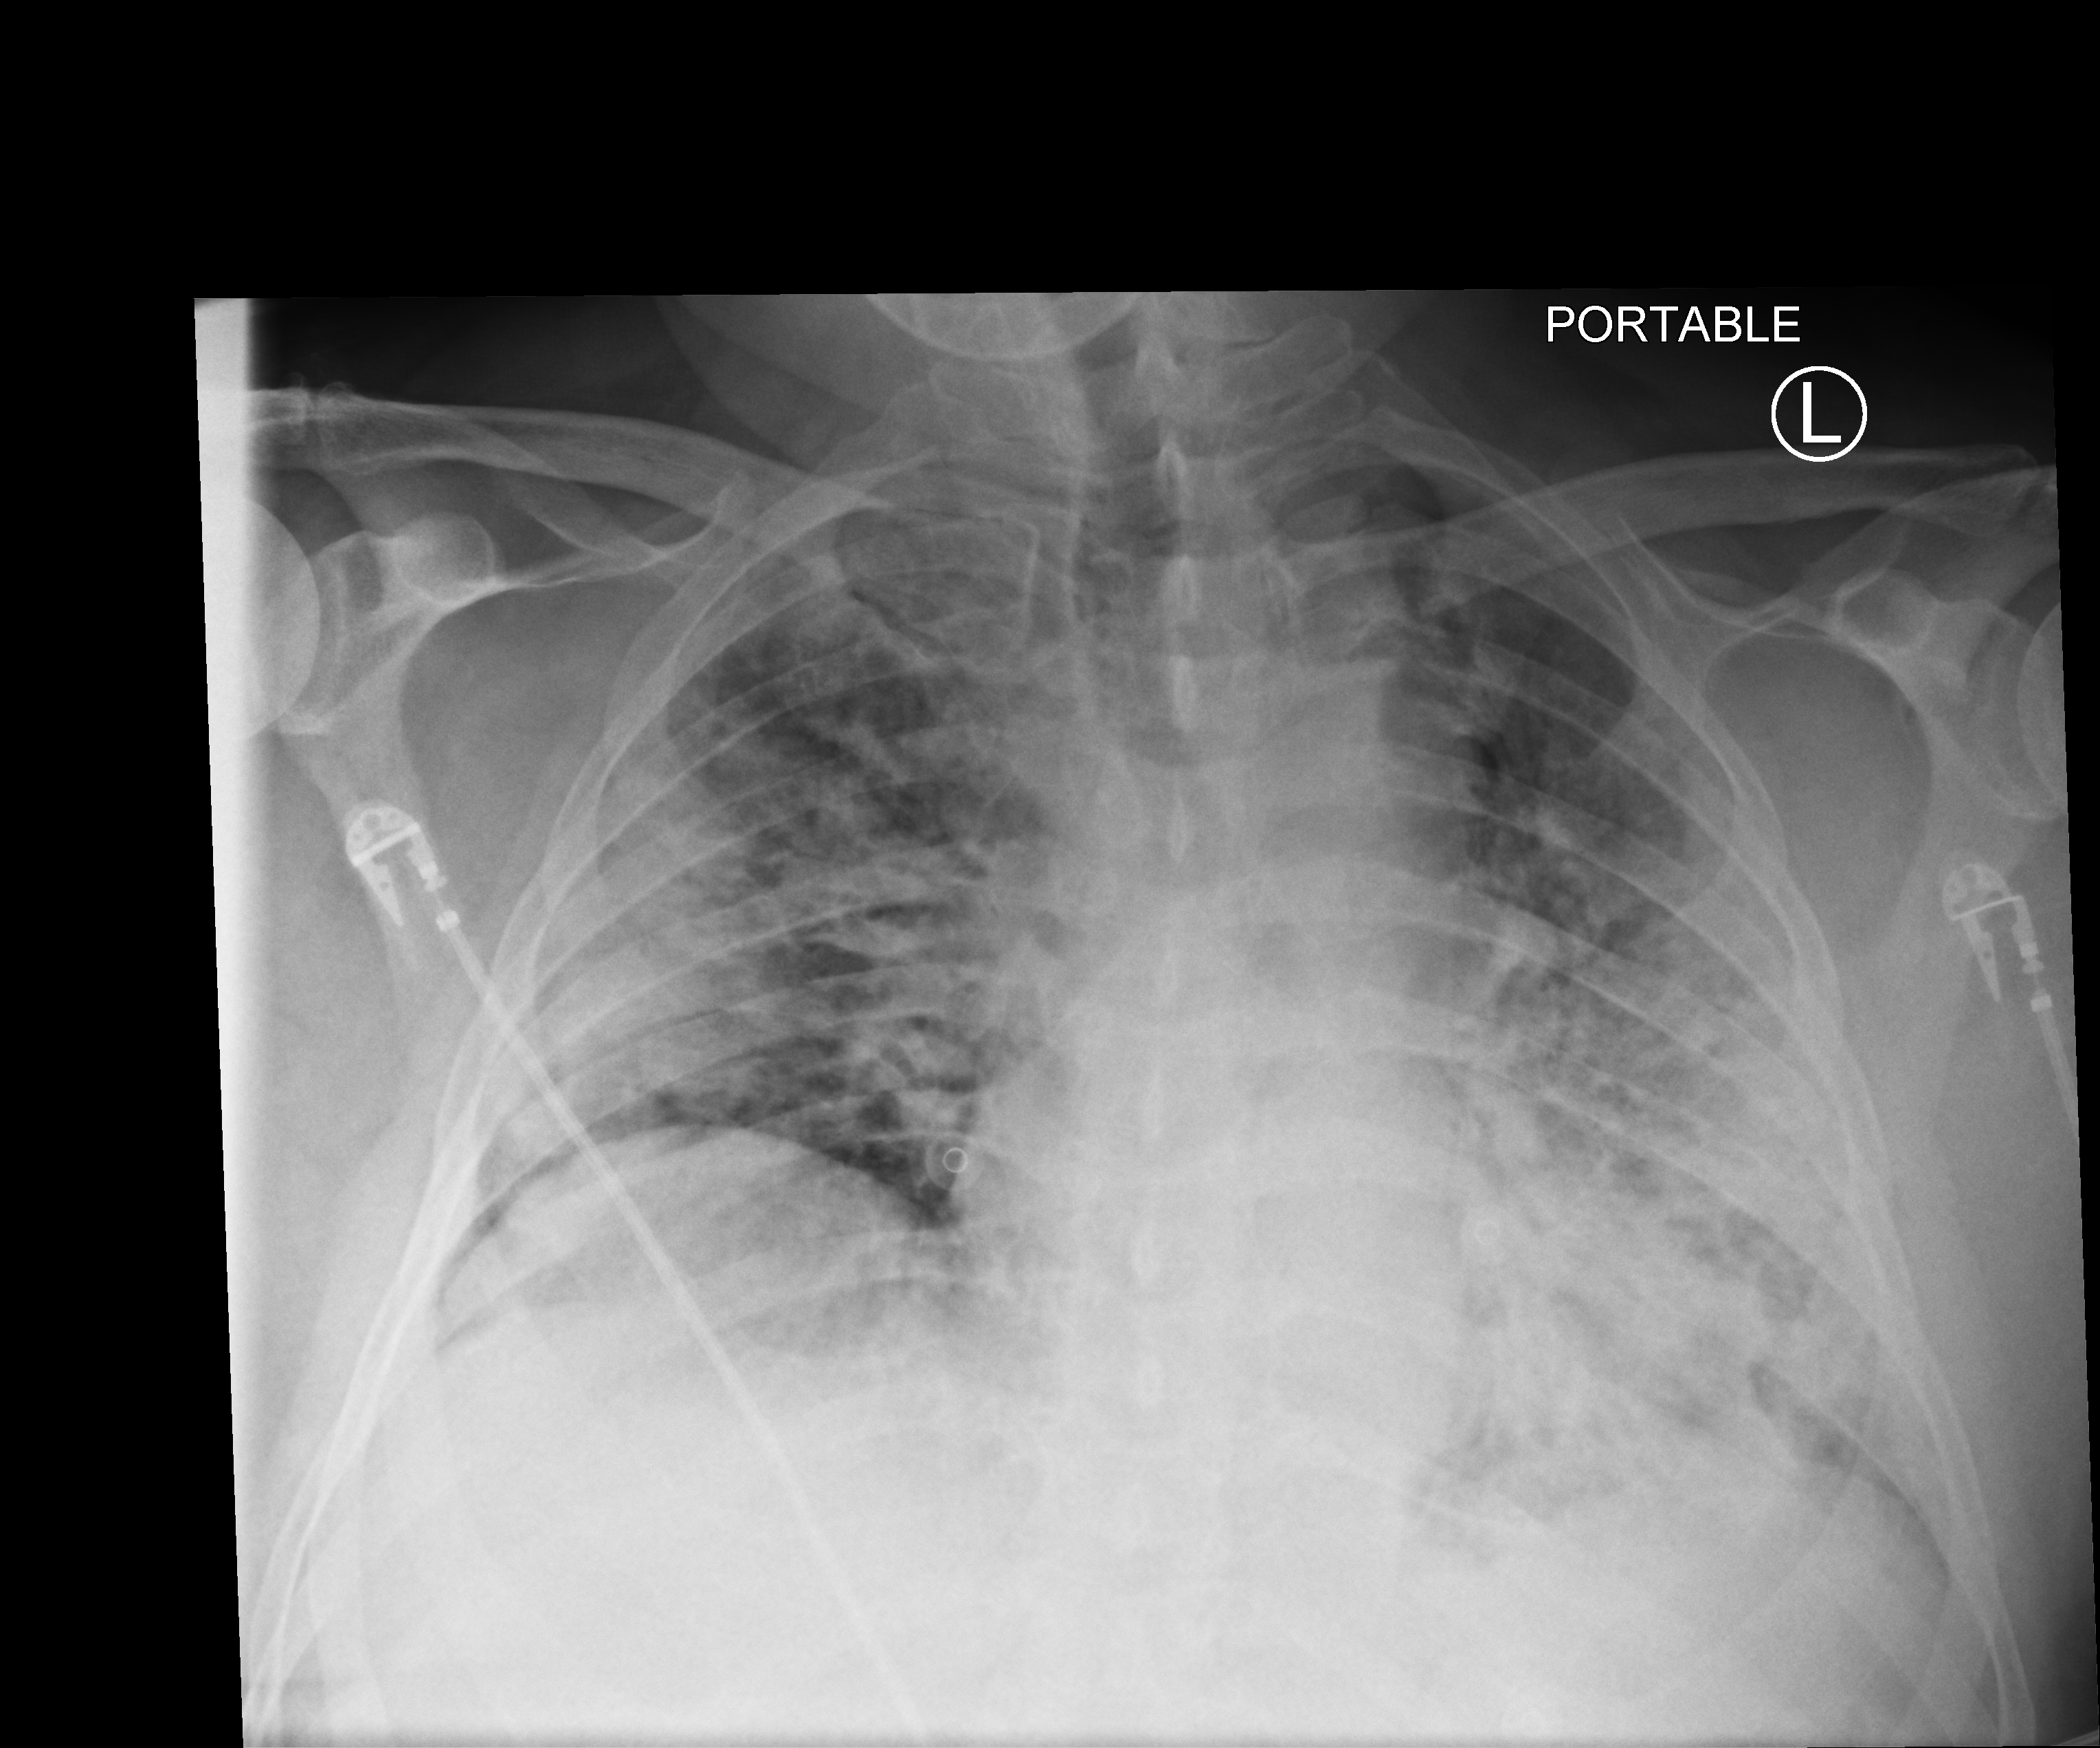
Frontal chest film.
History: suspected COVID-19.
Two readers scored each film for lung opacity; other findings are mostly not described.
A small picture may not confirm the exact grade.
Right lung: mixed opacity, mostly consolidation, involving 51–75%. Left lung: mixed opacity, mostly consolidation, involving 51–100% (readers differ).